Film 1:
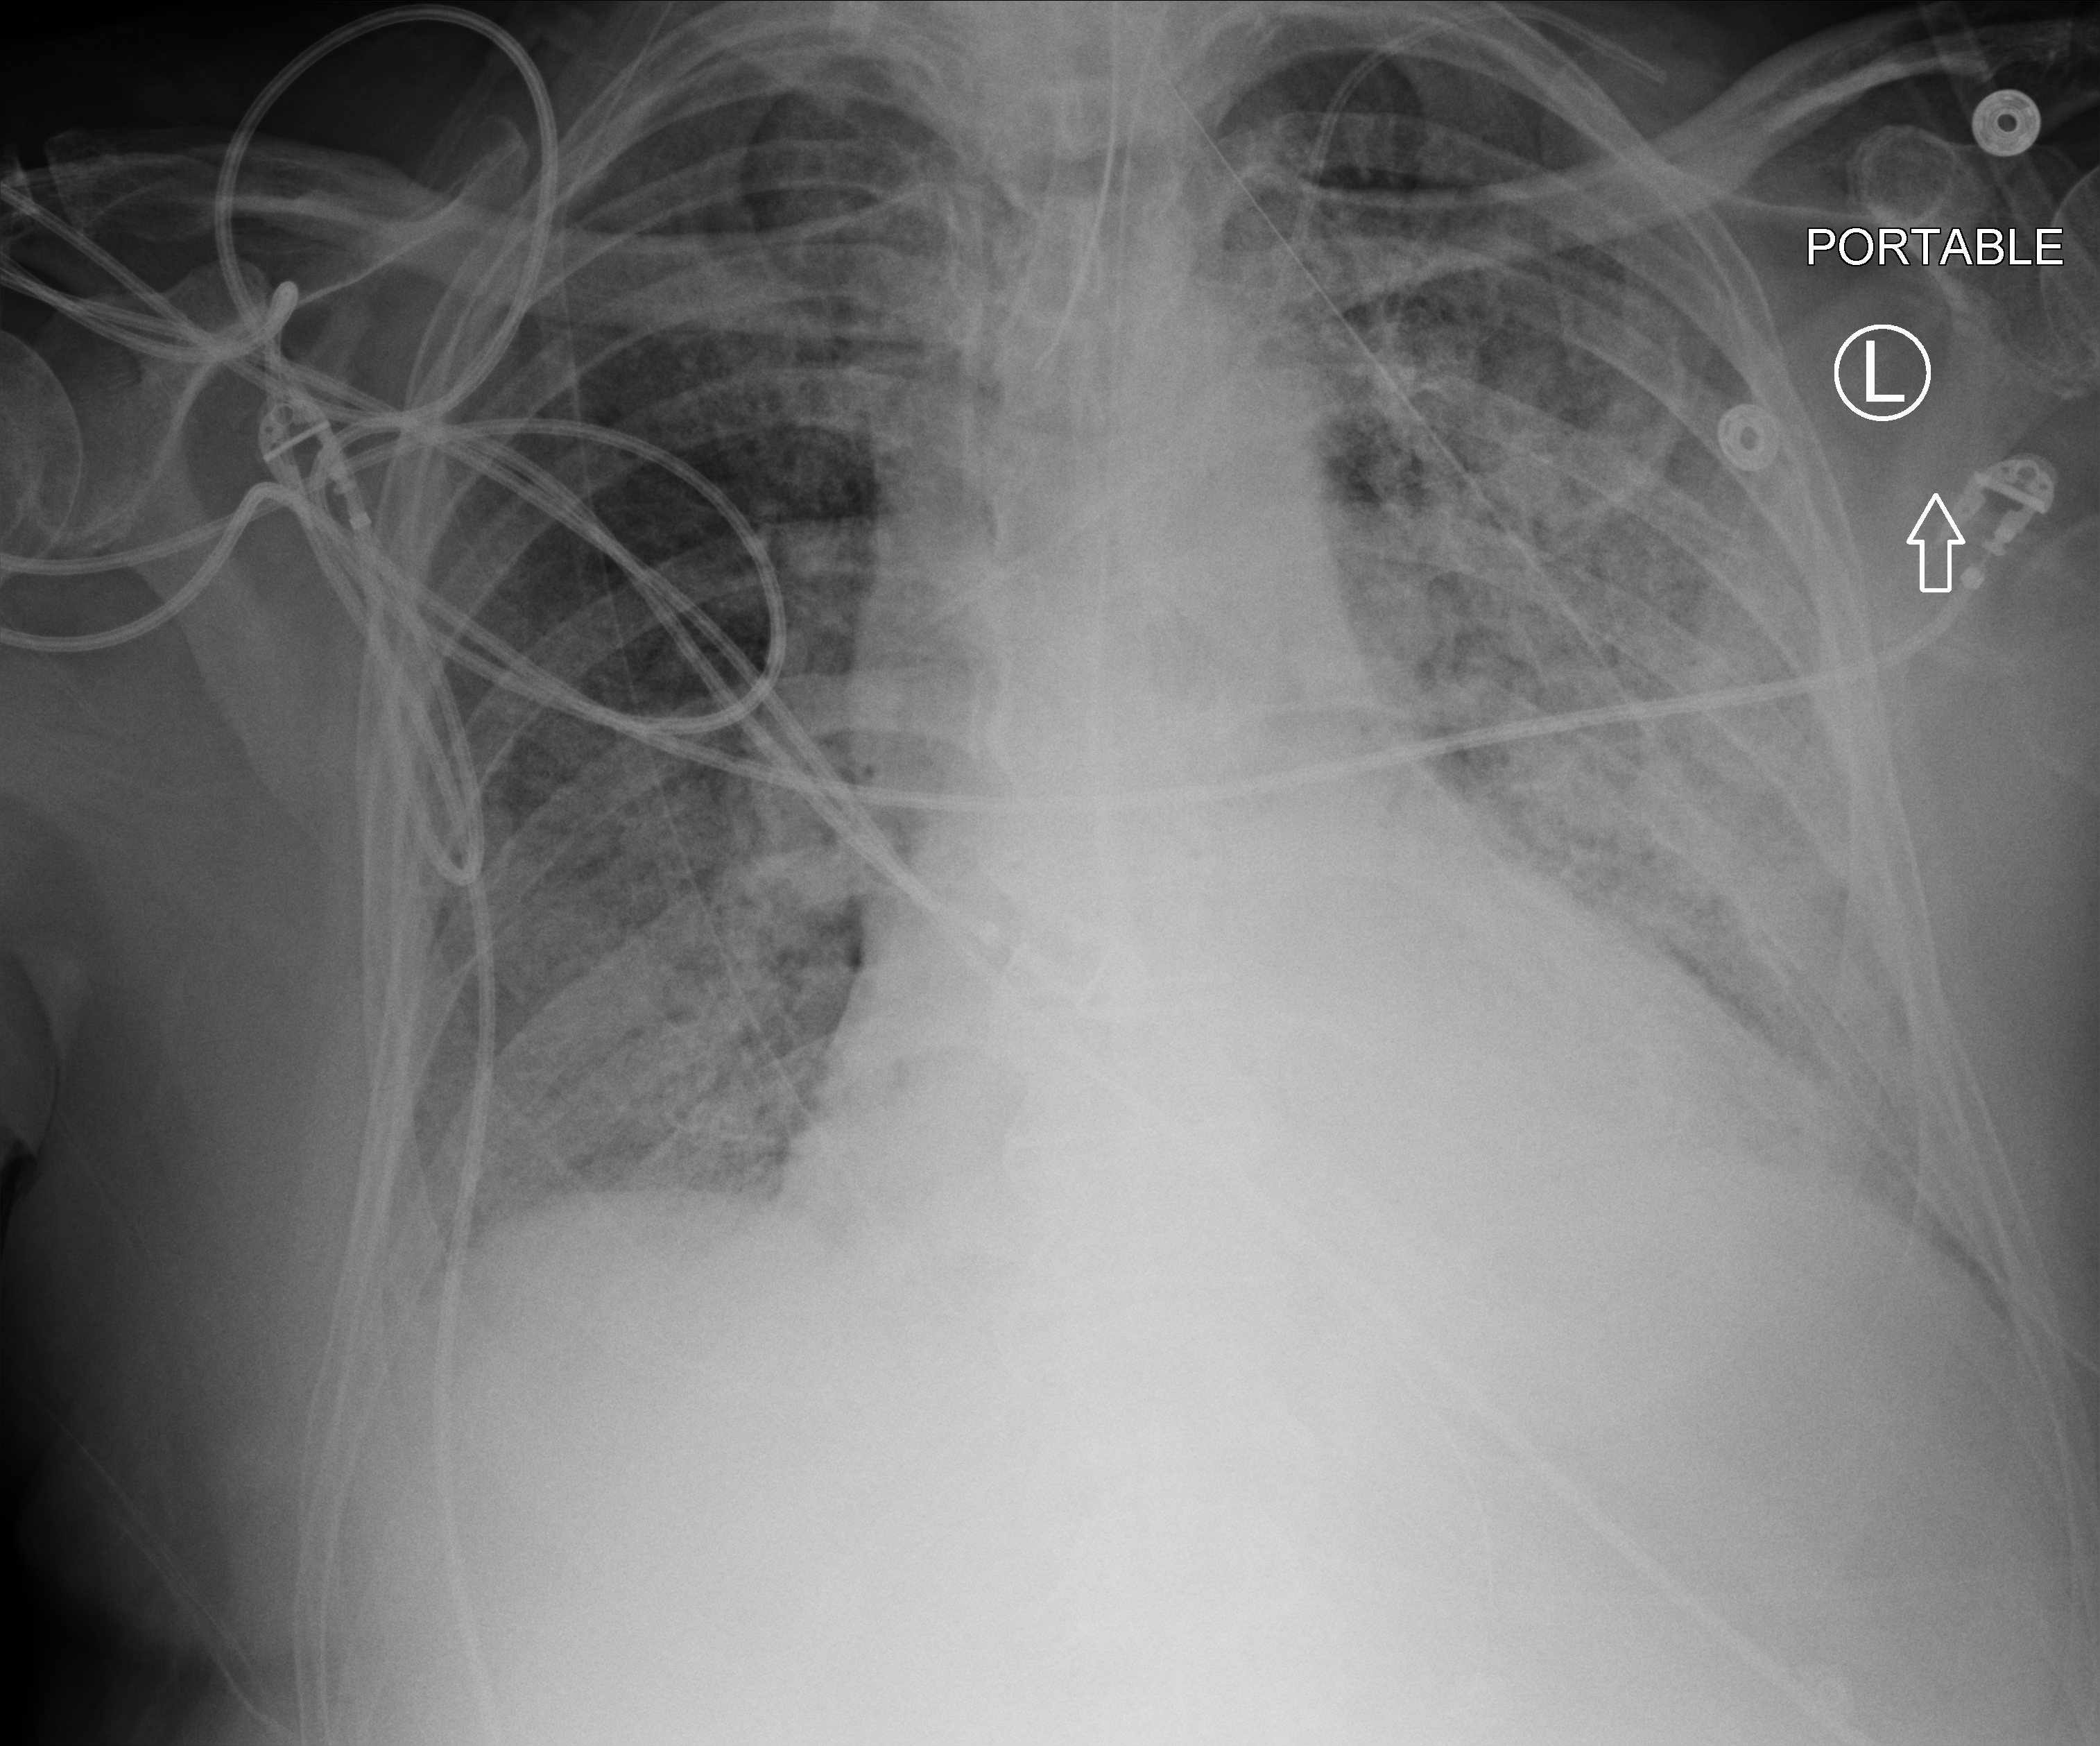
Frontal chest film.
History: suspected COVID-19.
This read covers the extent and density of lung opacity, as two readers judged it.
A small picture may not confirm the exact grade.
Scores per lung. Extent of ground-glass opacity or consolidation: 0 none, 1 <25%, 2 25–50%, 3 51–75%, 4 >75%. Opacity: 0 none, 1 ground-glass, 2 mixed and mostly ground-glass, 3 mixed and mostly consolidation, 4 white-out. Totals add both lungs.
Reader 1: extent right 3, left 4 (total 7); opacity right 1, left 3 (total 4).
Reader 2: extent right 2, left 4 (total 6); opacity right 1, left 3 (total 4).
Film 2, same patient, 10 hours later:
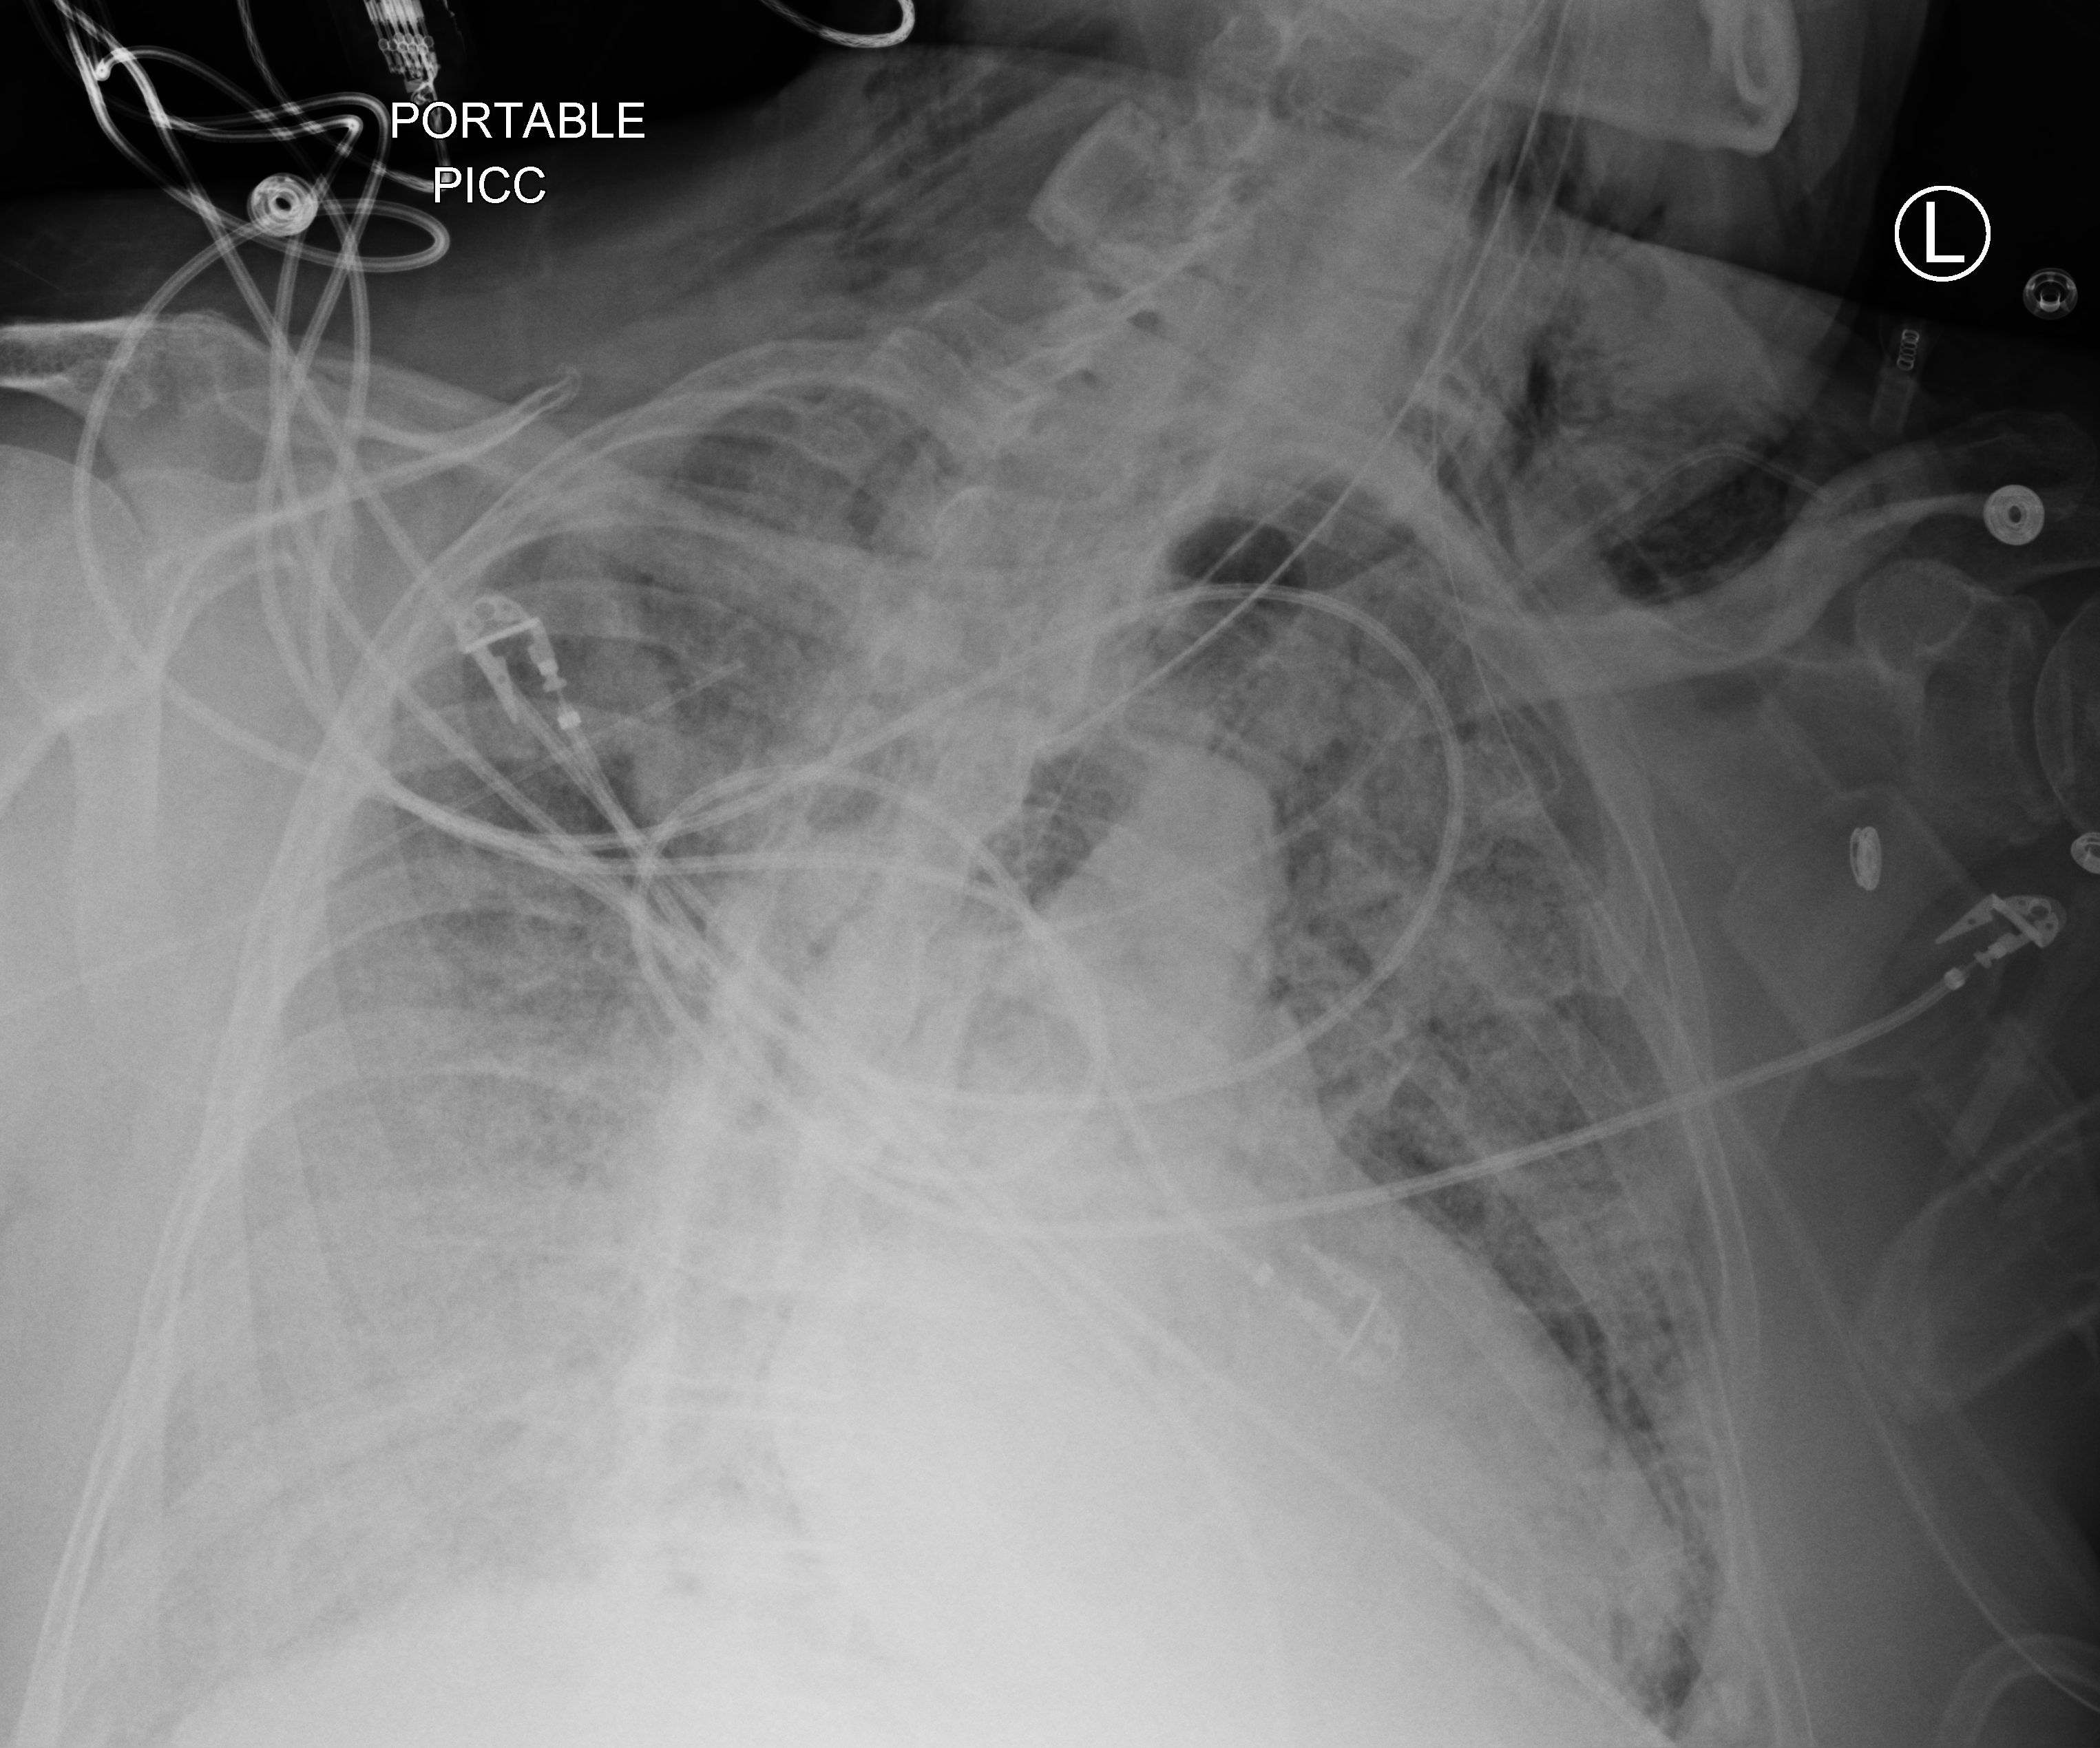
Reader 1: extent right 4, left 4 (total 8); opacity right 3, left 3 (total 6).
Reader 2: extent right 4, left 4 (total 8); opacity right 3, left 3 (total 6).
Mean total extent rose from 6.5 of 8 on the first film to 8 on the last.